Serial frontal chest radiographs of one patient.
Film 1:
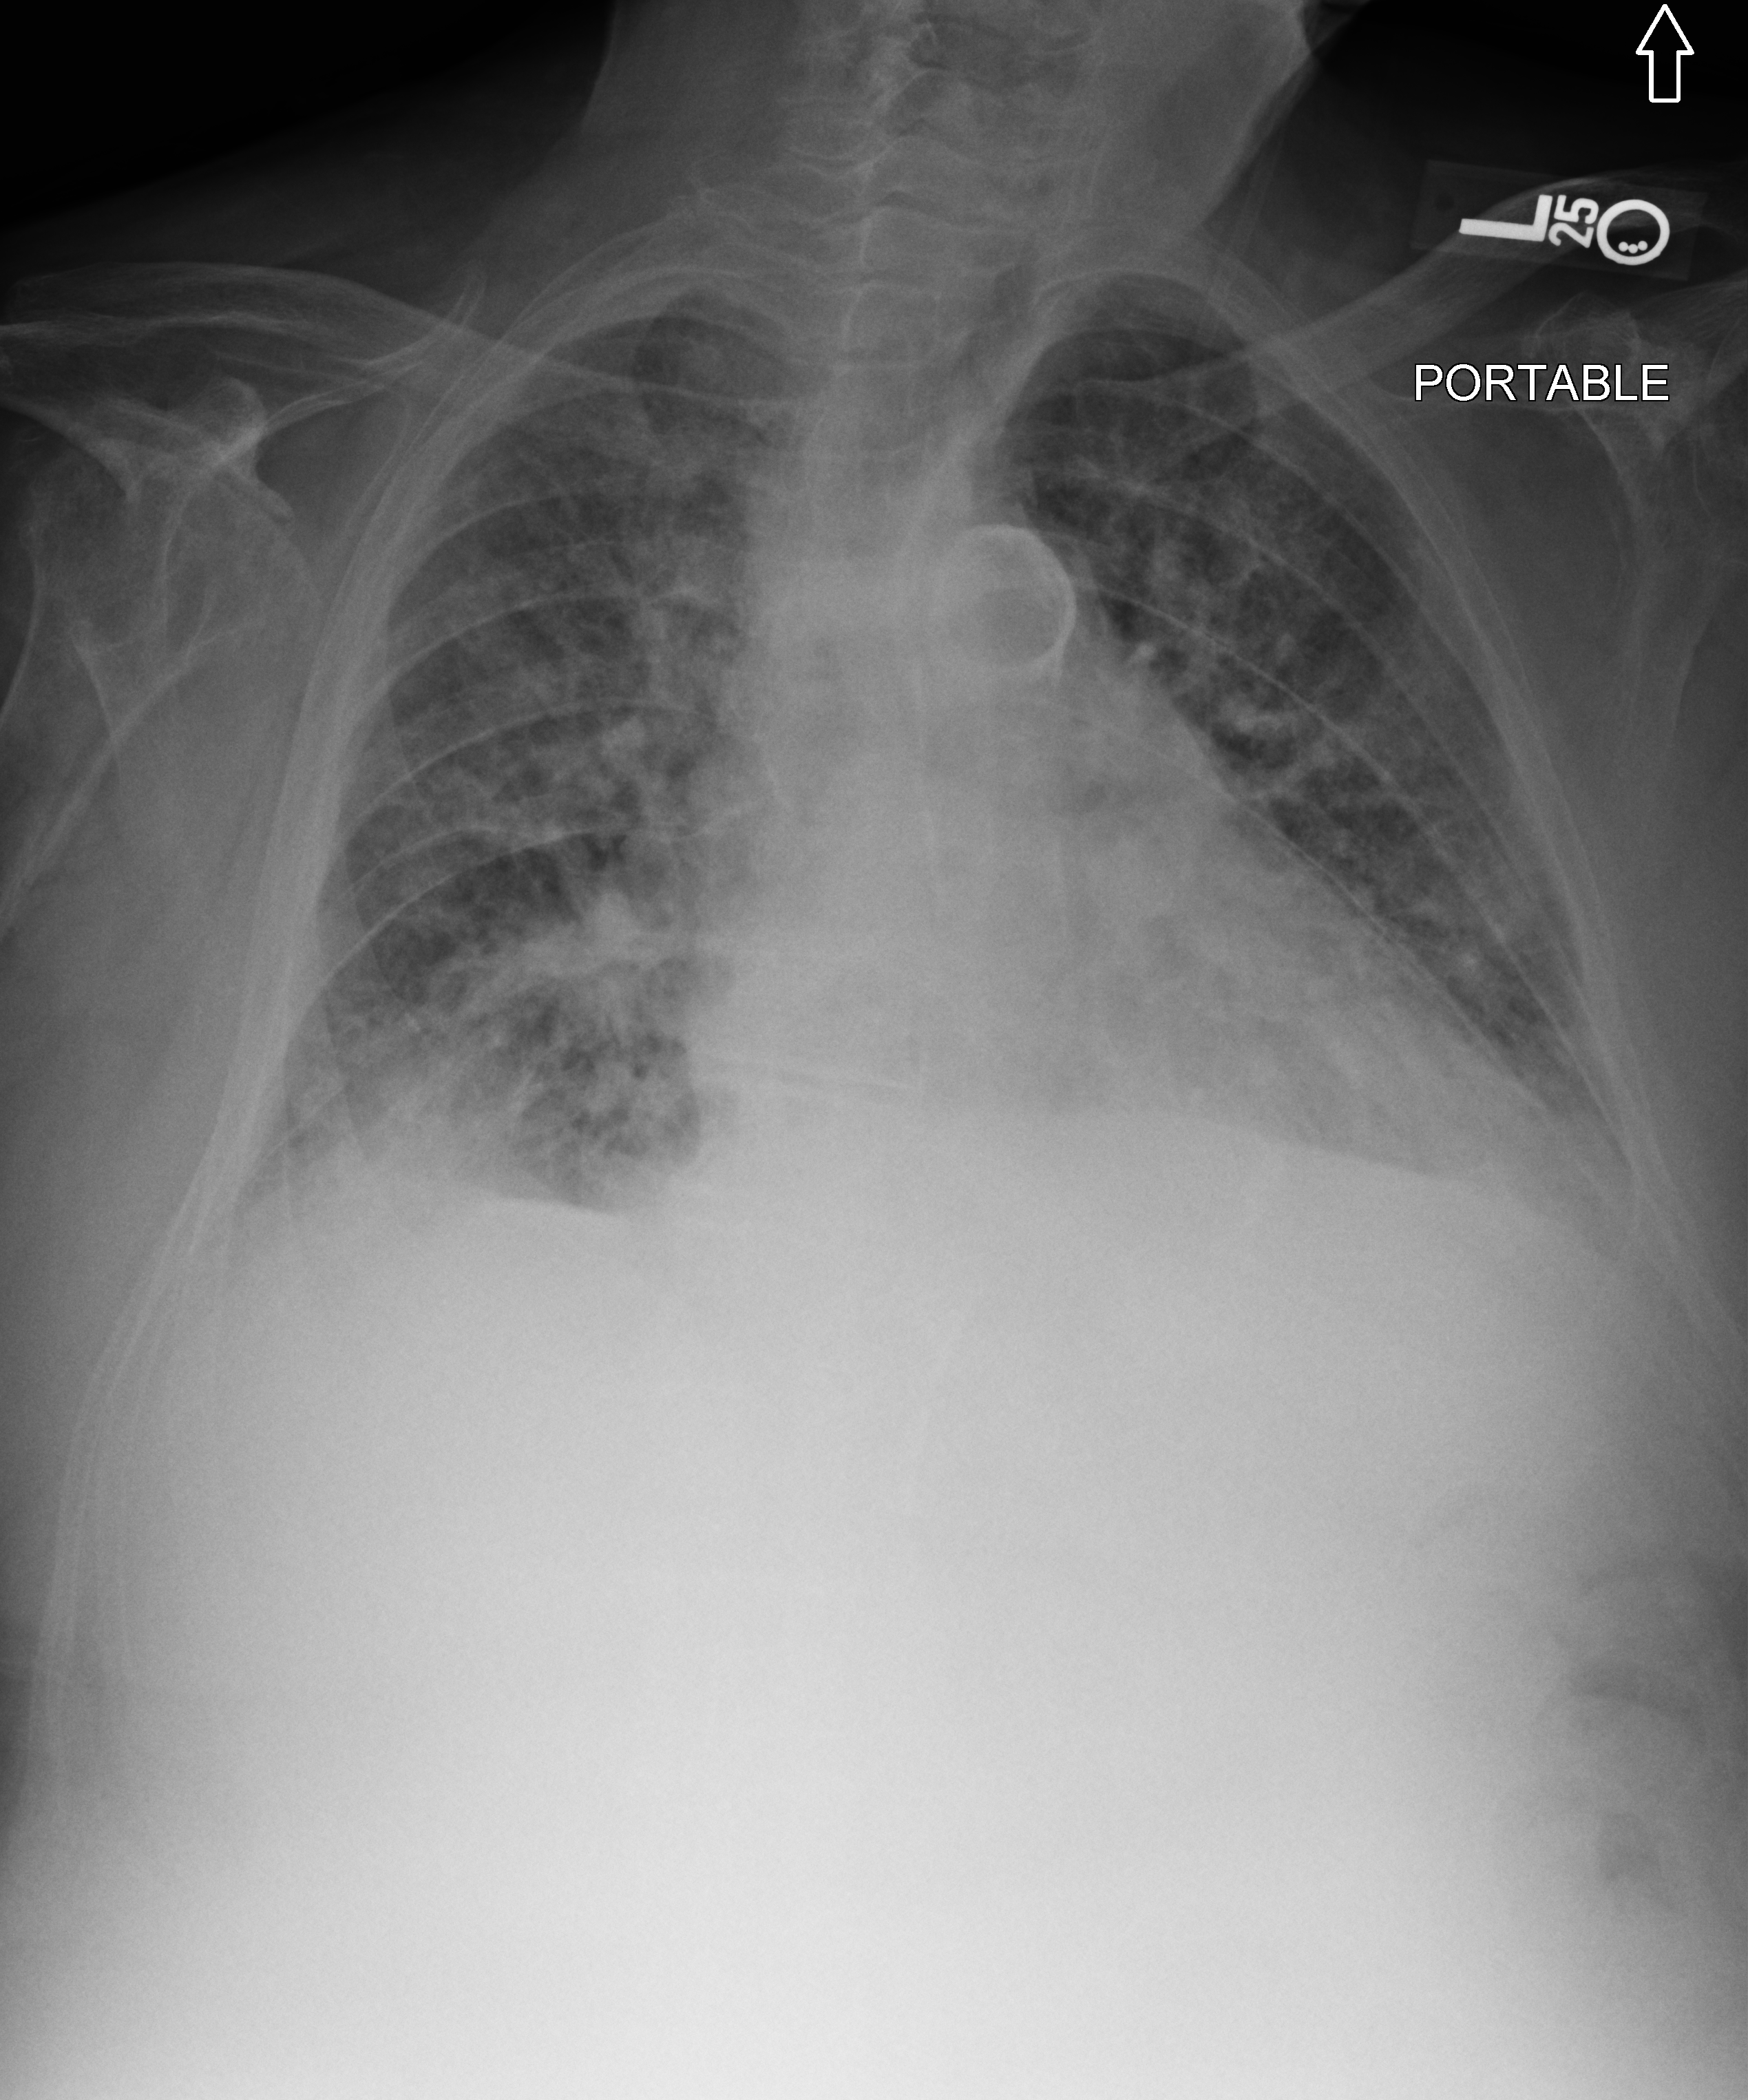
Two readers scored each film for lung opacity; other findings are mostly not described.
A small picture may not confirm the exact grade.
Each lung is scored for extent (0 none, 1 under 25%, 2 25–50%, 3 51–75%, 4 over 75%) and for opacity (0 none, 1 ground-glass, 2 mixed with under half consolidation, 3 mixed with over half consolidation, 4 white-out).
Reader 1: extent right 4, left 4 (total 8); opacity right 2, left 1 (total 3).
Reader 2: extent right 4, left 4 (total 8); opacity right 2, left 2 (total 4).
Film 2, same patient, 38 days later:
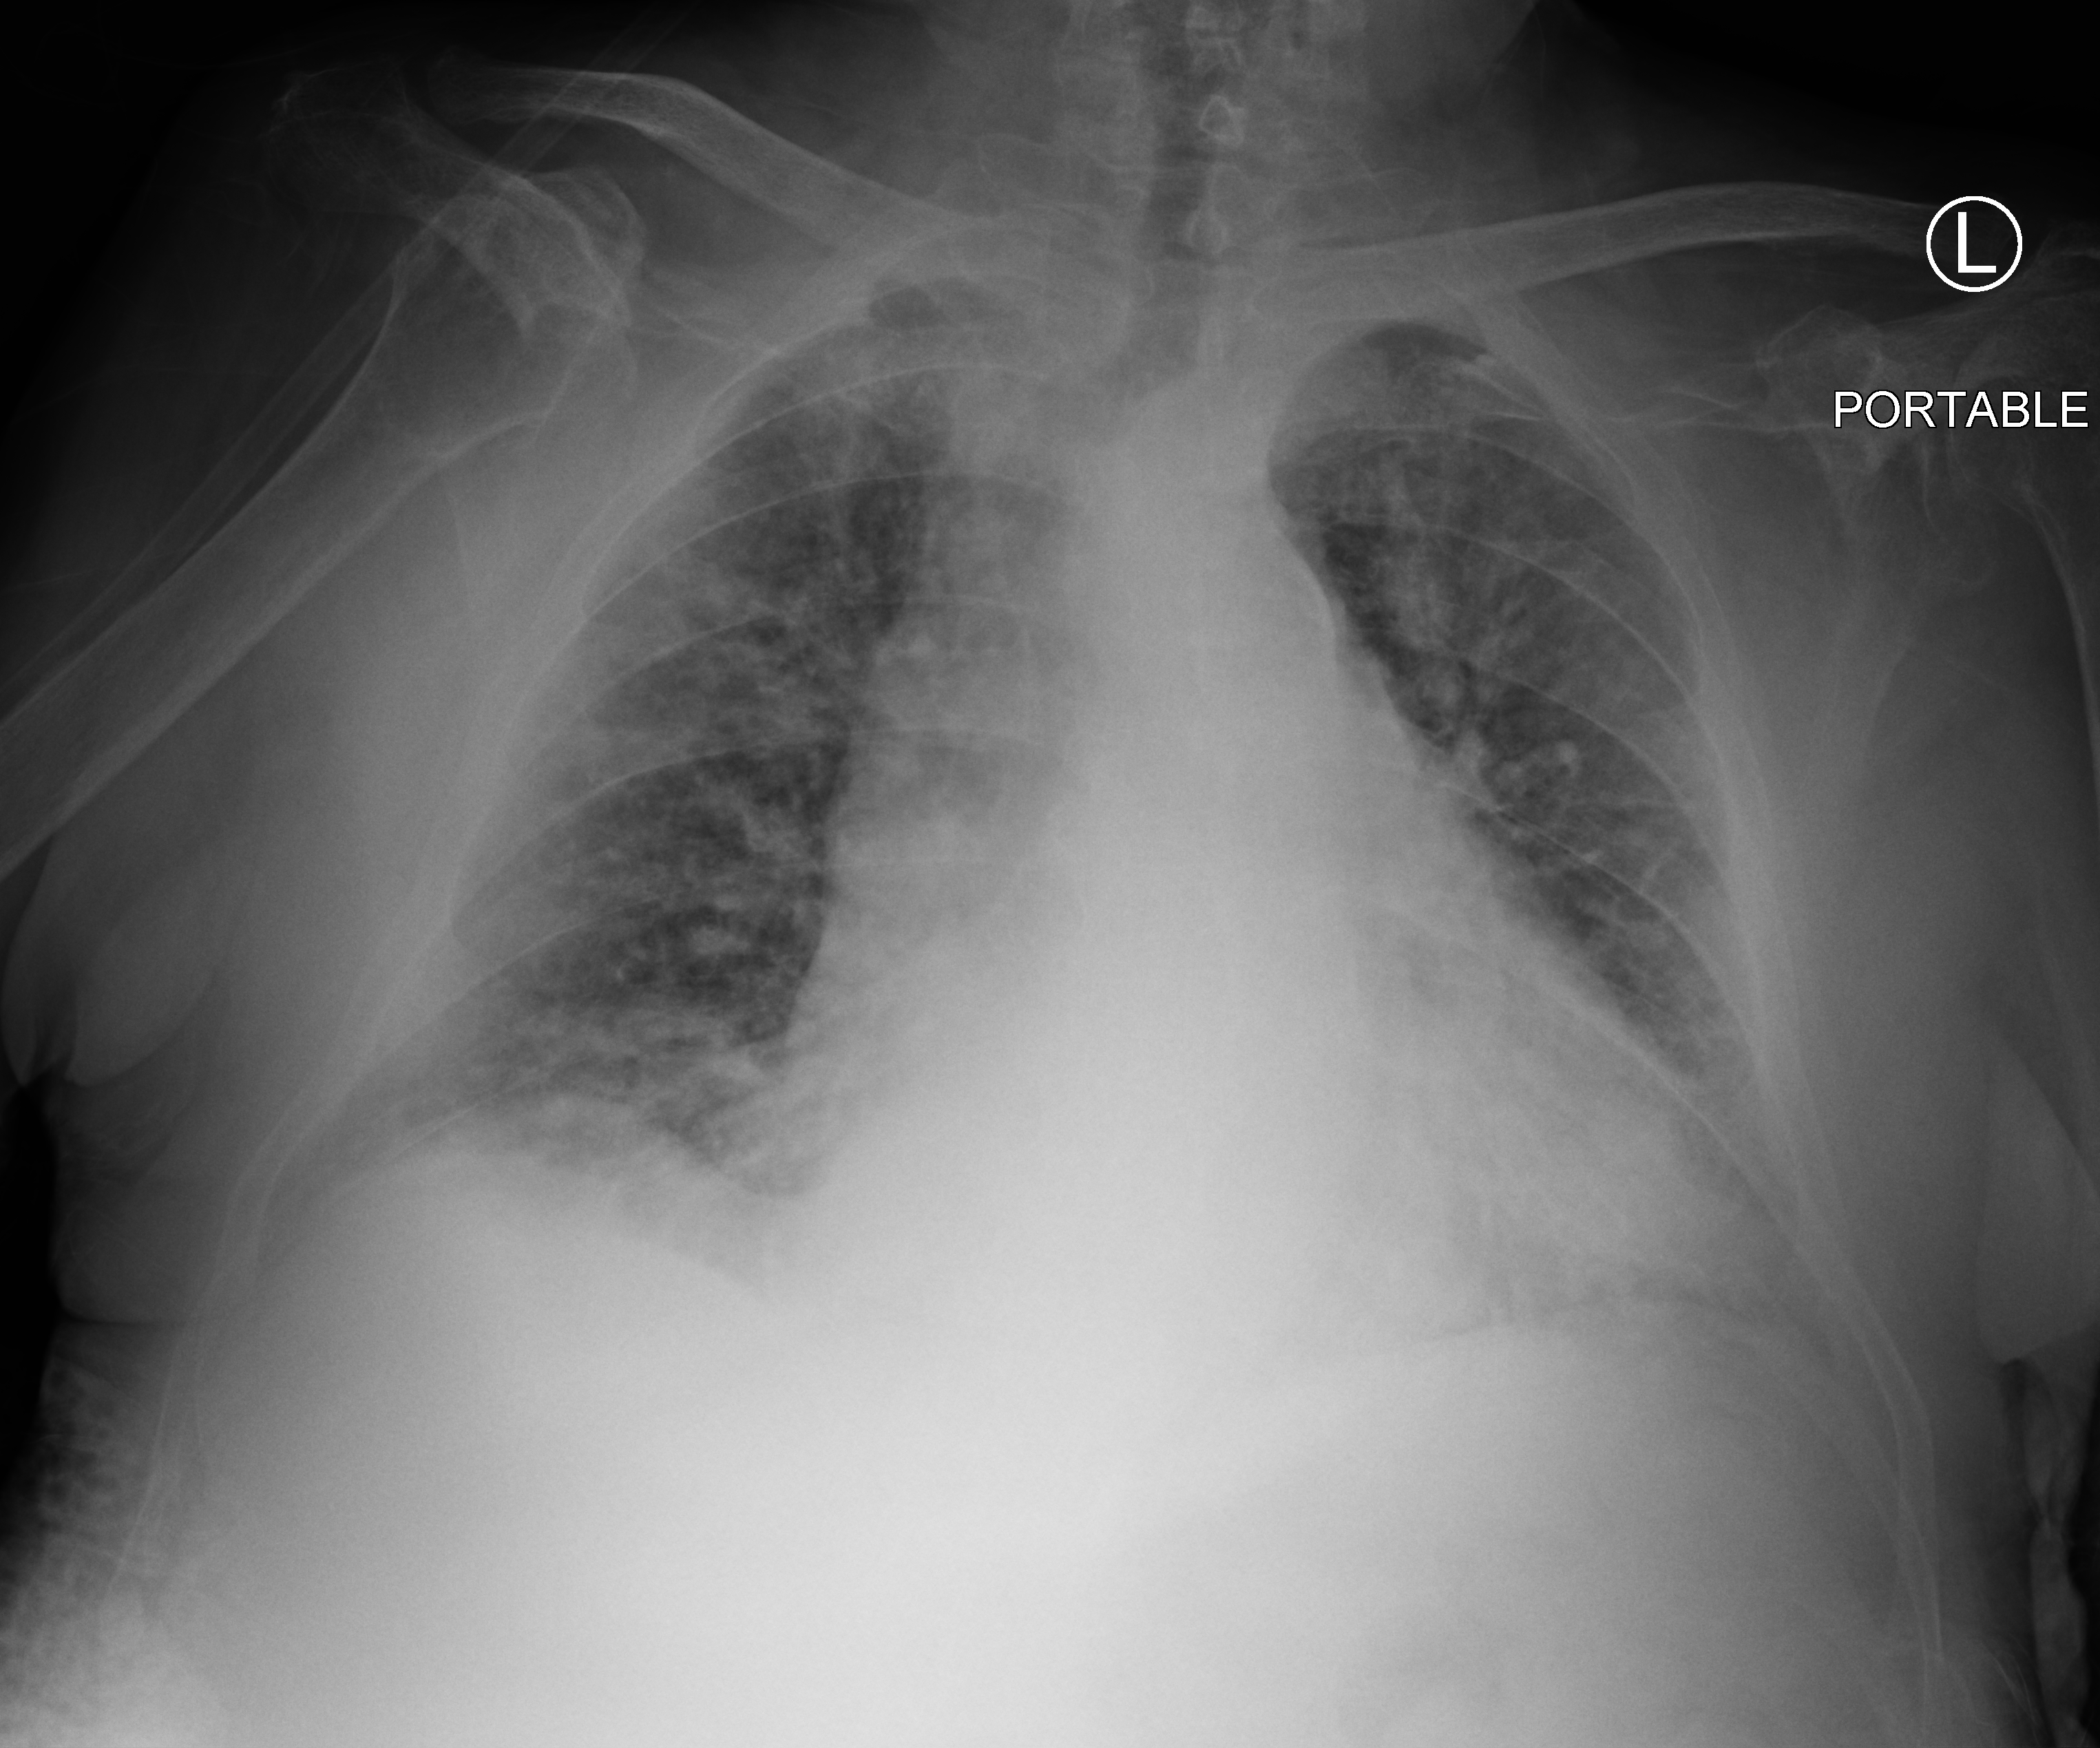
Reader 1: extent right 4, left 4 (total 8); opacity right 1, left 1 (total 2).
Reader 2: extent right 4, left 4 (total 8); opacity right 2, left 2 (total 4).
Mean total extent is 8 of 8 on both the first and the last film.